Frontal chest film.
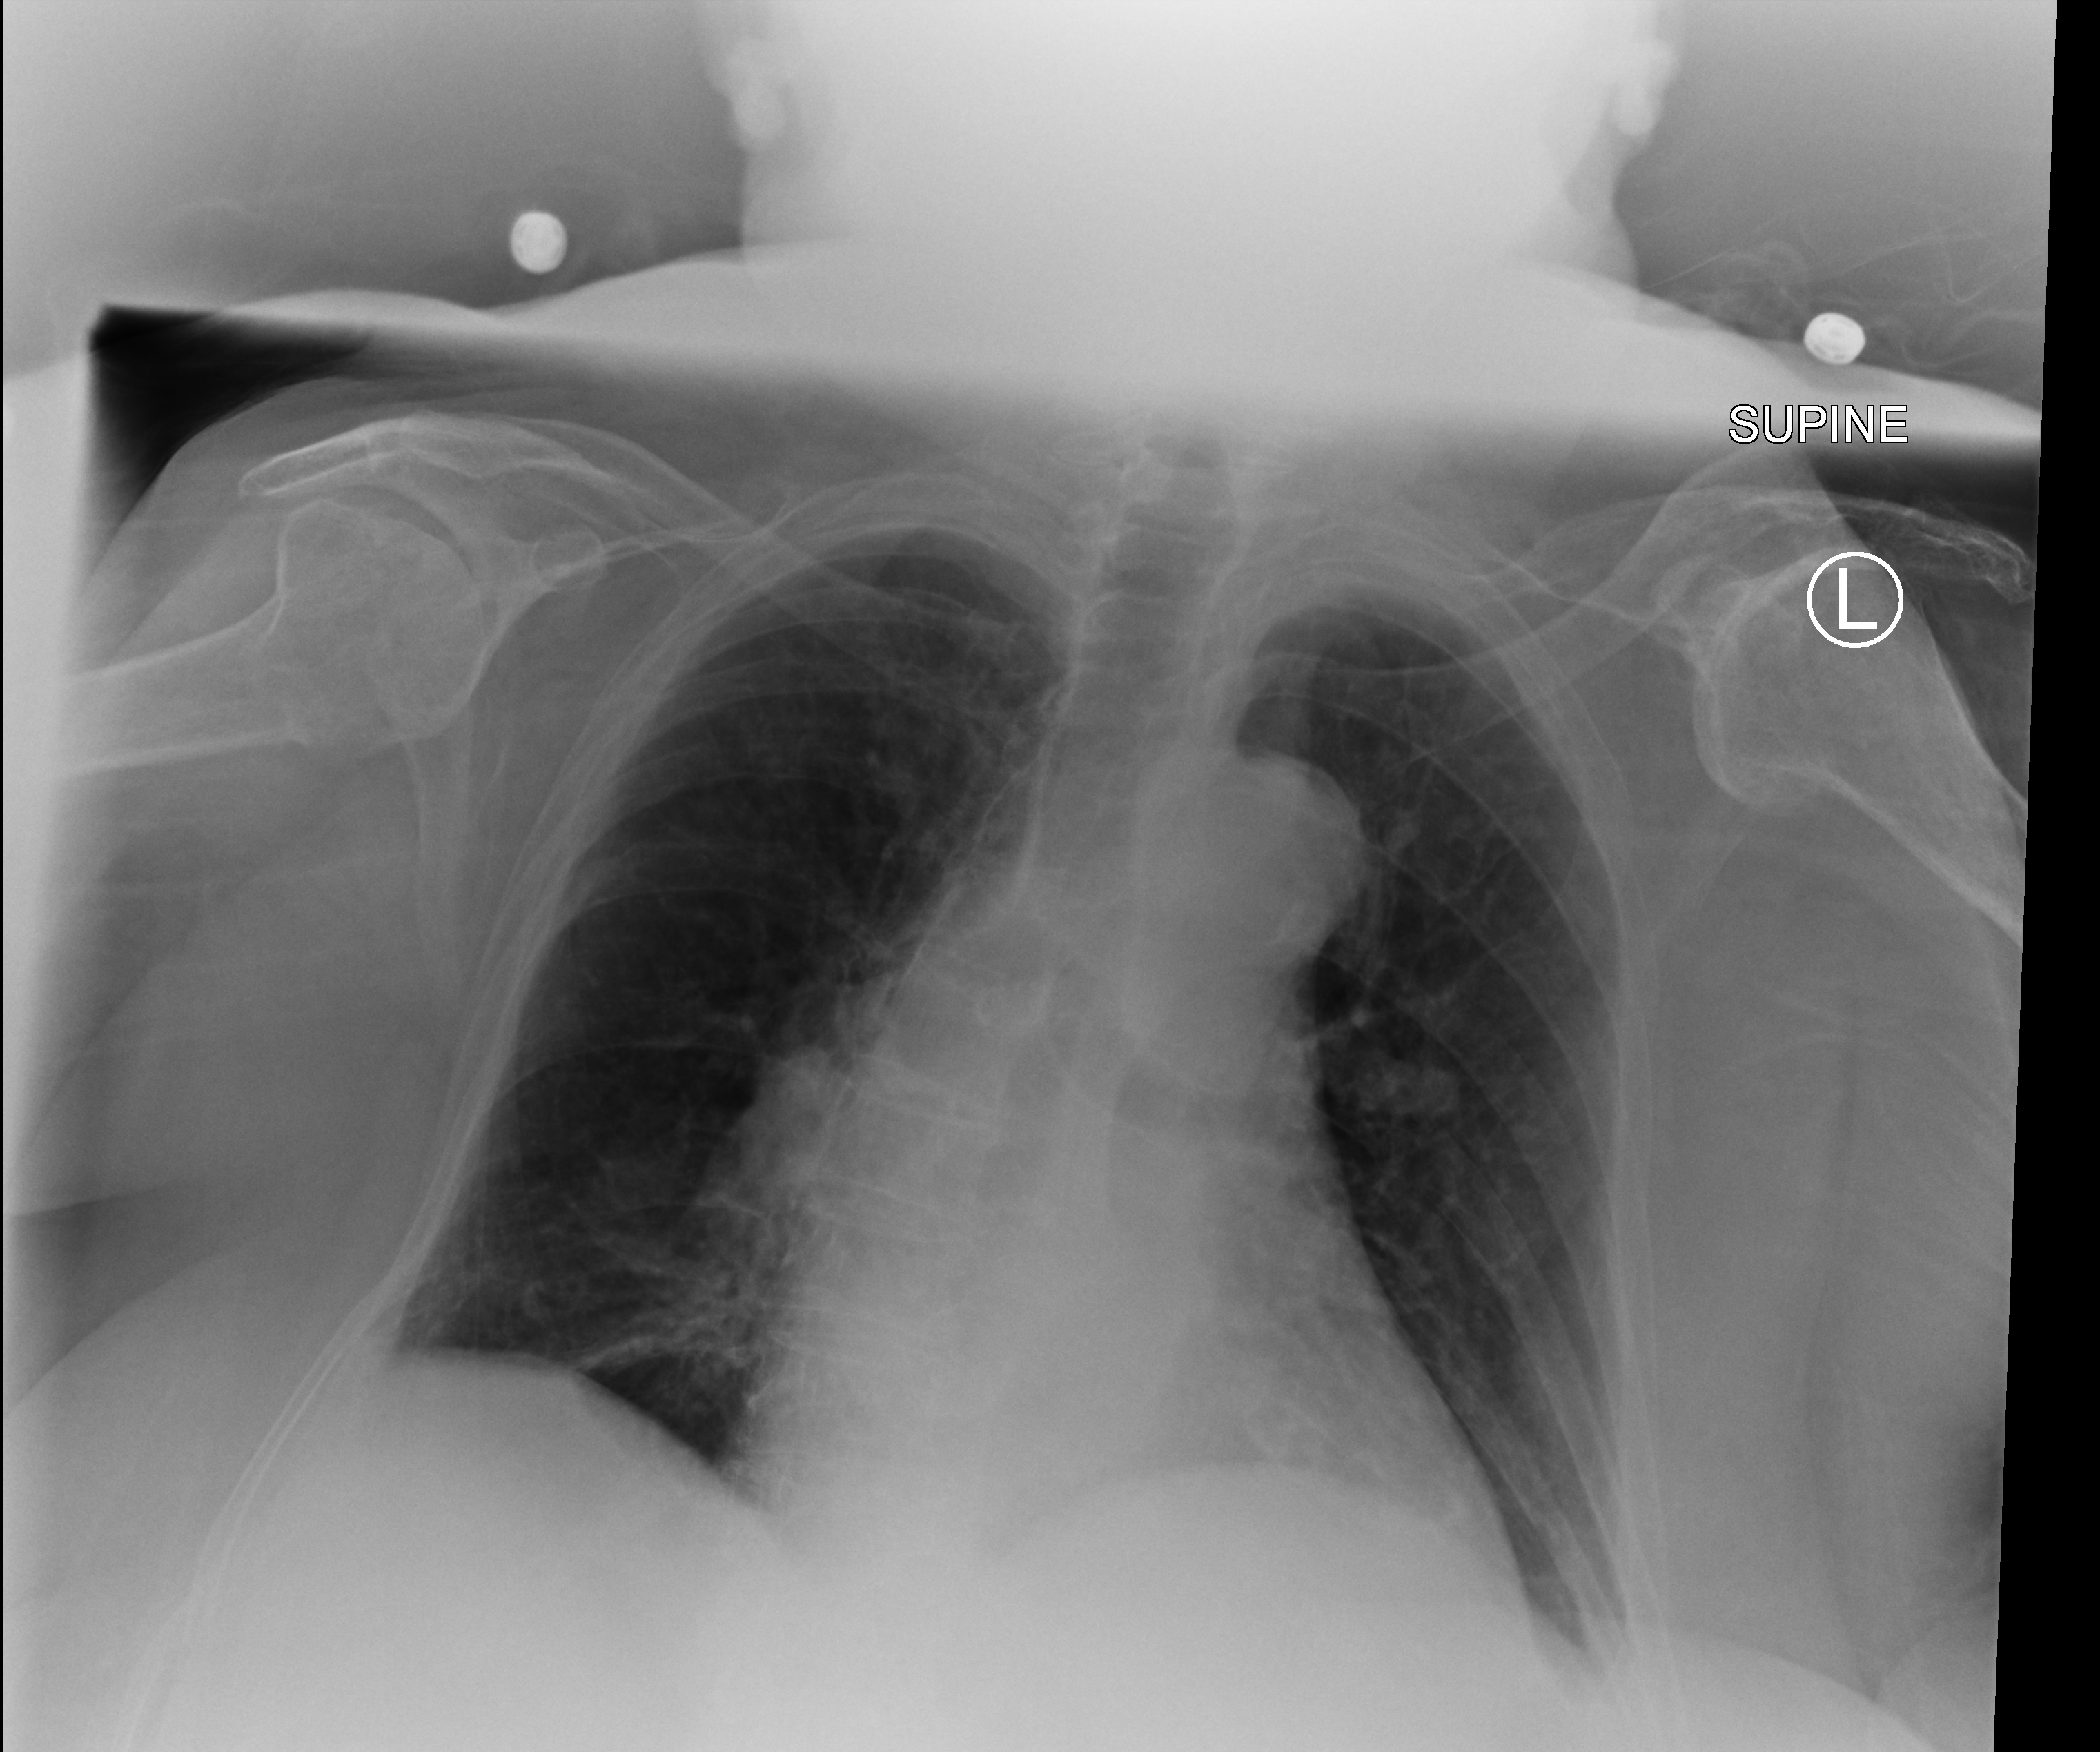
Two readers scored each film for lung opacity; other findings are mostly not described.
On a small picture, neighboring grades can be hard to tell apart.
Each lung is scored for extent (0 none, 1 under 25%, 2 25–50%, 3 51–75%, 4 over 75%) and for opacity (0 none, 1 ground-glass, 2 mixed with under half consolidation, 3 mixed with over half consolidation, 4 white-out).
Reader 1: extent right 0, left 0 (total 0); opacity right 0, left 0 (total 0).
Reader 2: extent right 1, left 0 (total 1); opacity right 1, left 0 (total 1).